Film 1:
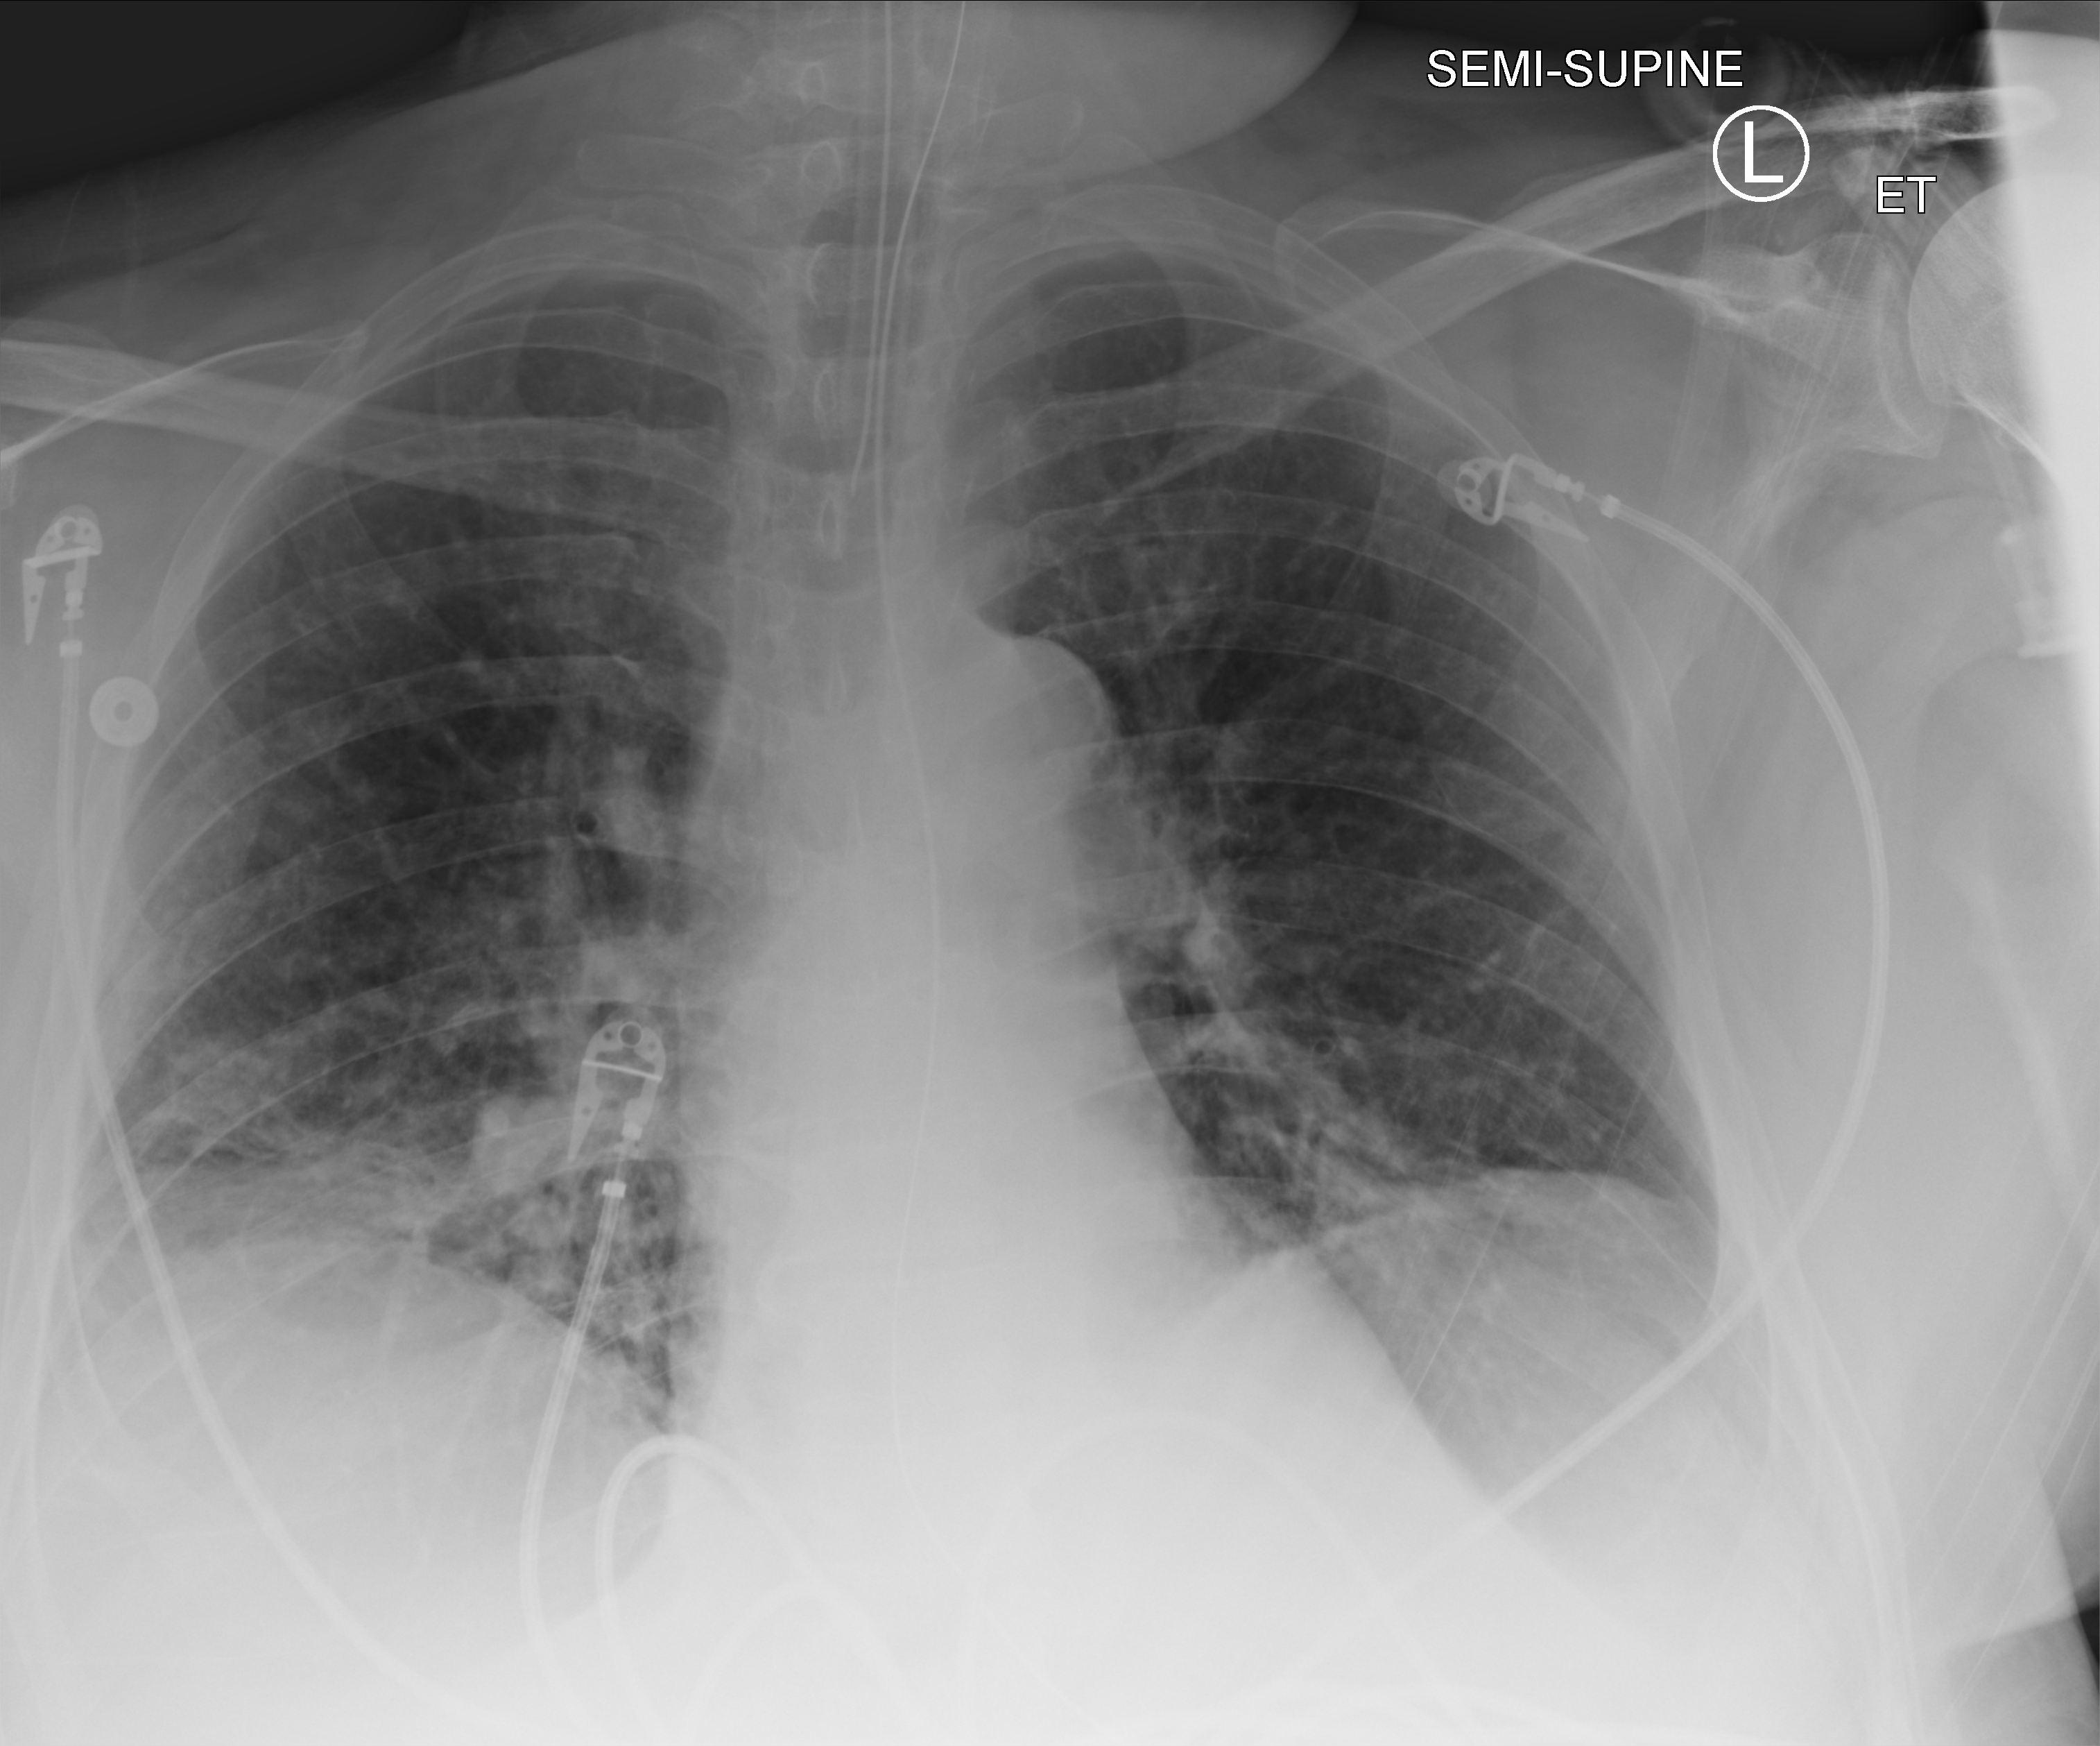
Frontal chest film.
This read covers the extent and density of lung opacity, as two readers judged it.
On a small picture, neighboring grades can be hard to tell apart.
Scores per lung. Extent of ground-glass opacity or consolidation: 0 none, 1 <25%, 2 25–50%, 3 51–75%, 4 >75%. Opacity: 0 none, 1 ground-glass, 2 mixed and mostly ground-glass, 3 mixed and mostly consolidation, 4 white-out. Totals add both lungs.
Reader 1: extent right 1, left 1 (total 2); opacity right 2, left 1 (total 3).
Reader 2: extent right 1, left 1 (total 2); opacity right 2, left 1 (total 3).
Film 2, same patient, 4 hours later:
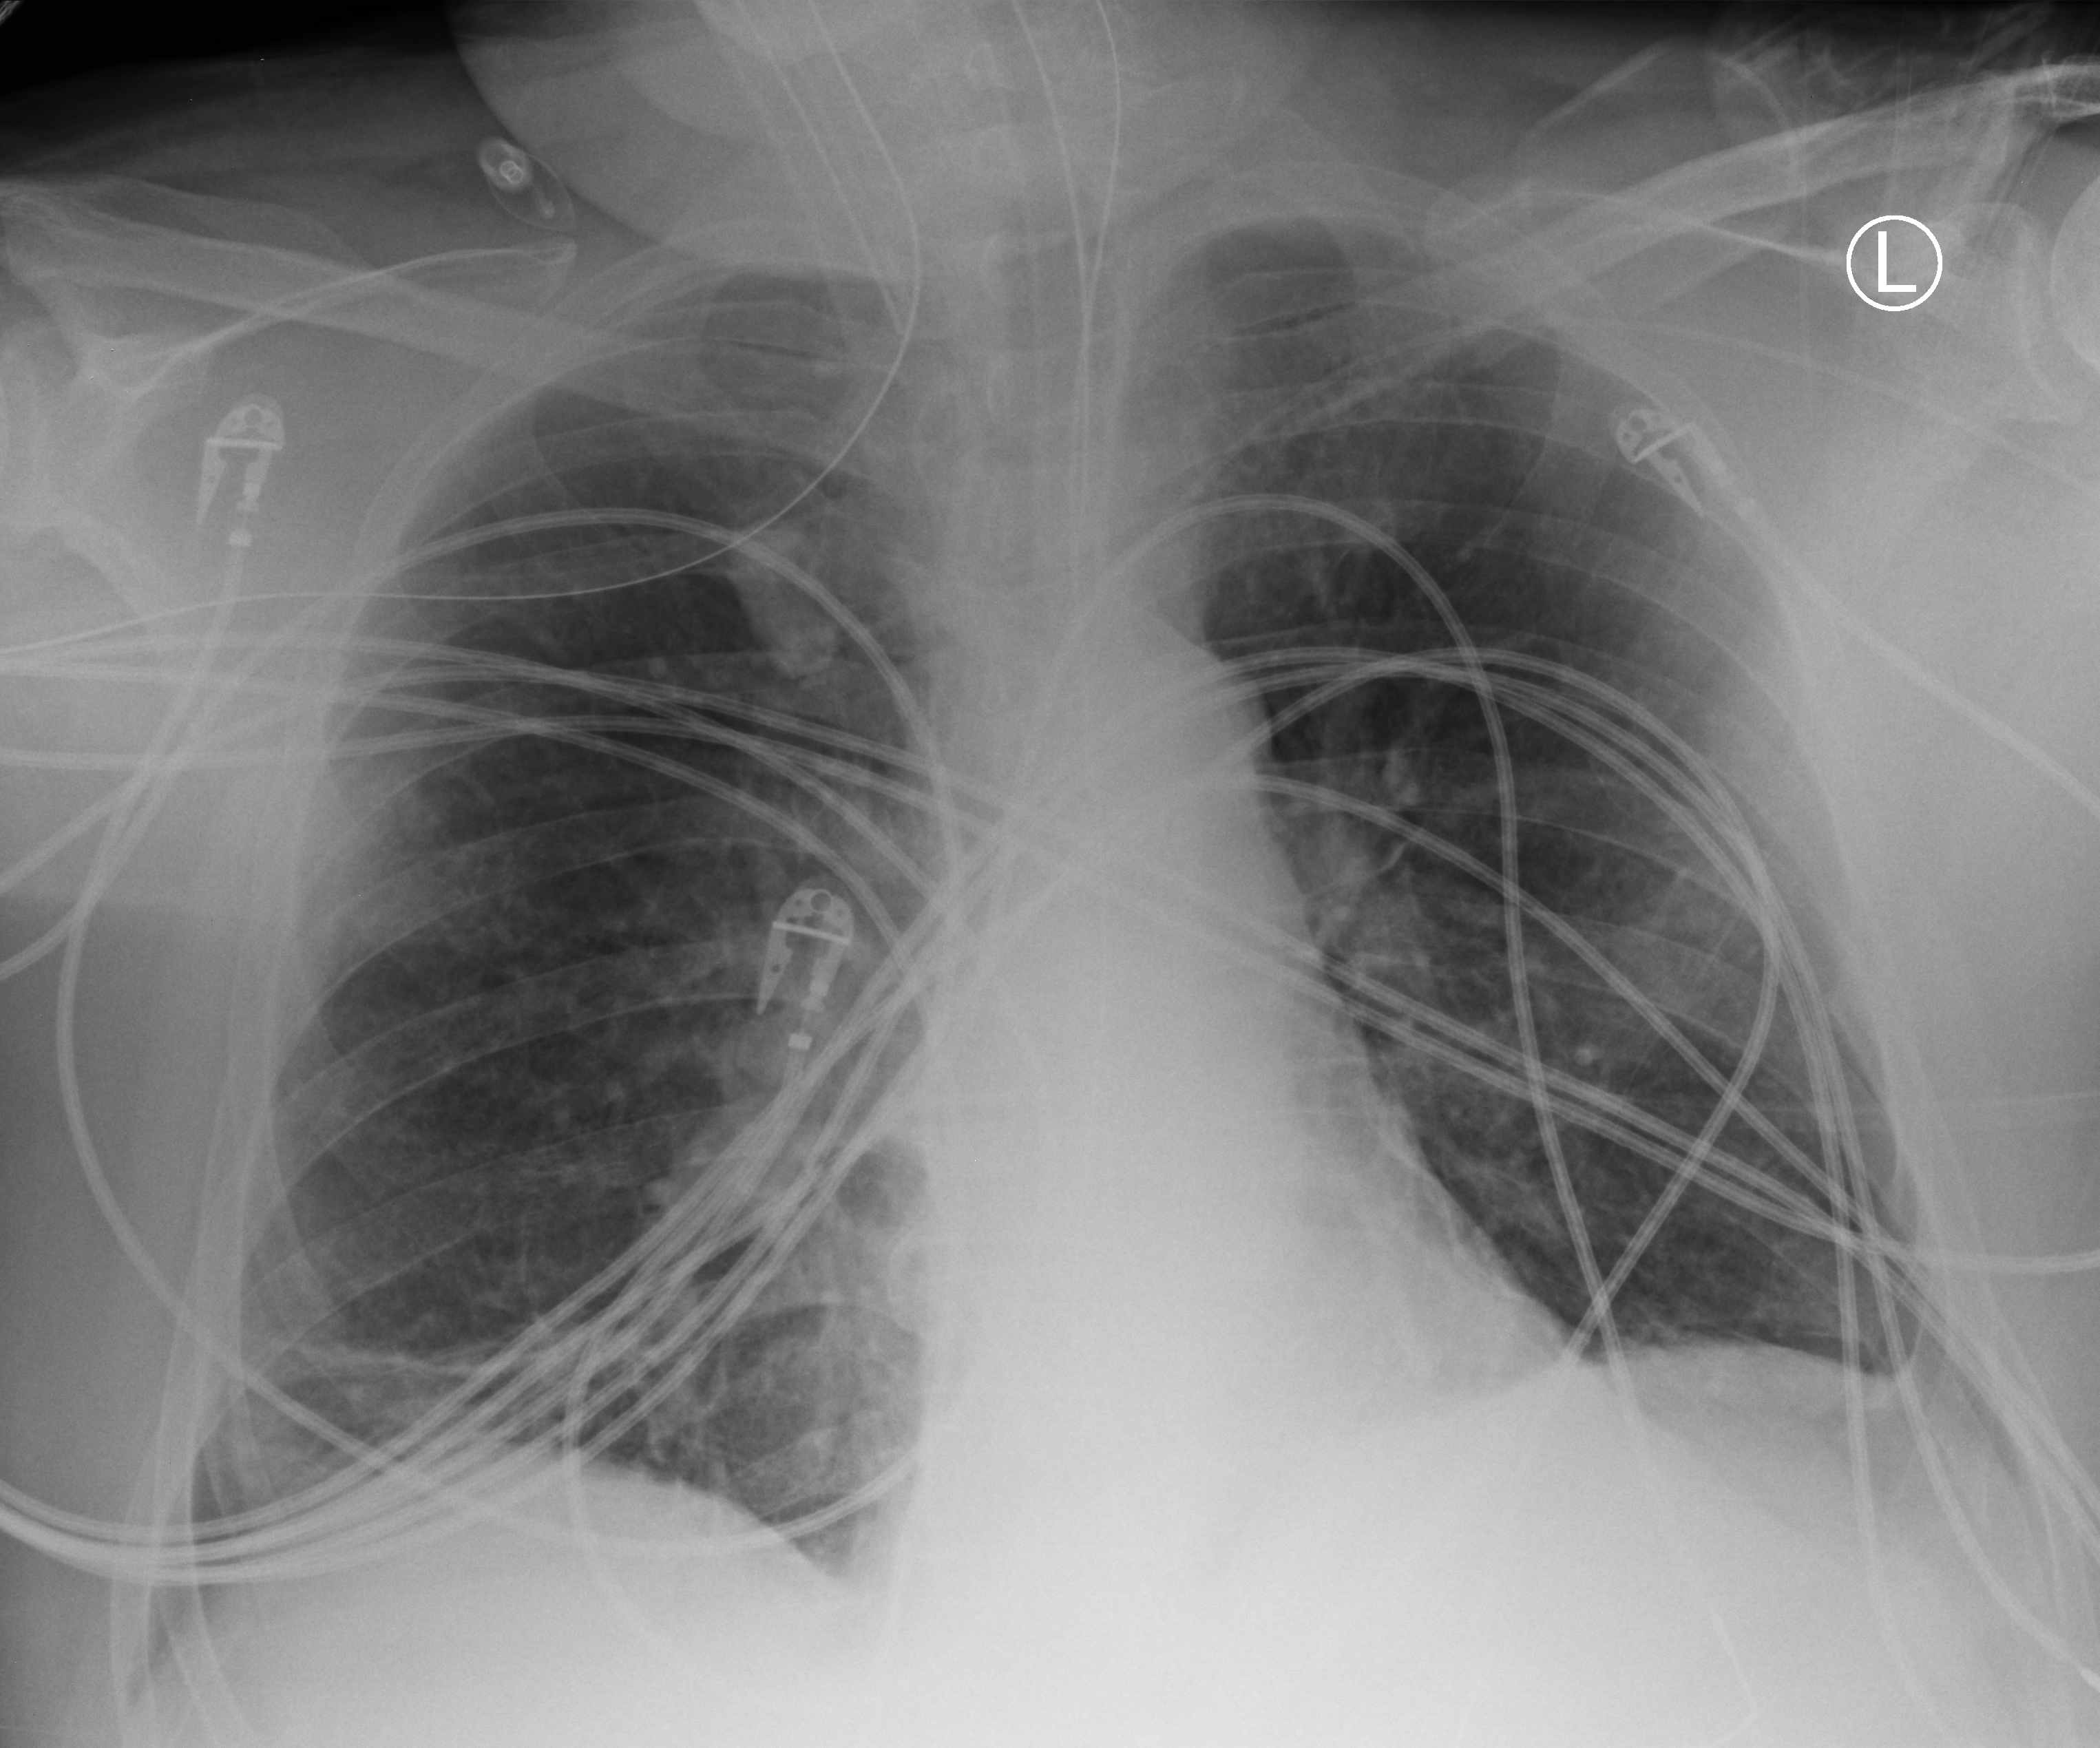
Reader 1: extent right 1, left 1 (total 2); opacity right 1, left 1 (total 2).
Reader 2: extent right 1, left 1 (total 2); opacity right 1, left 2 (total 3).
The first and last films have the same mean total extent, 2 of 8.